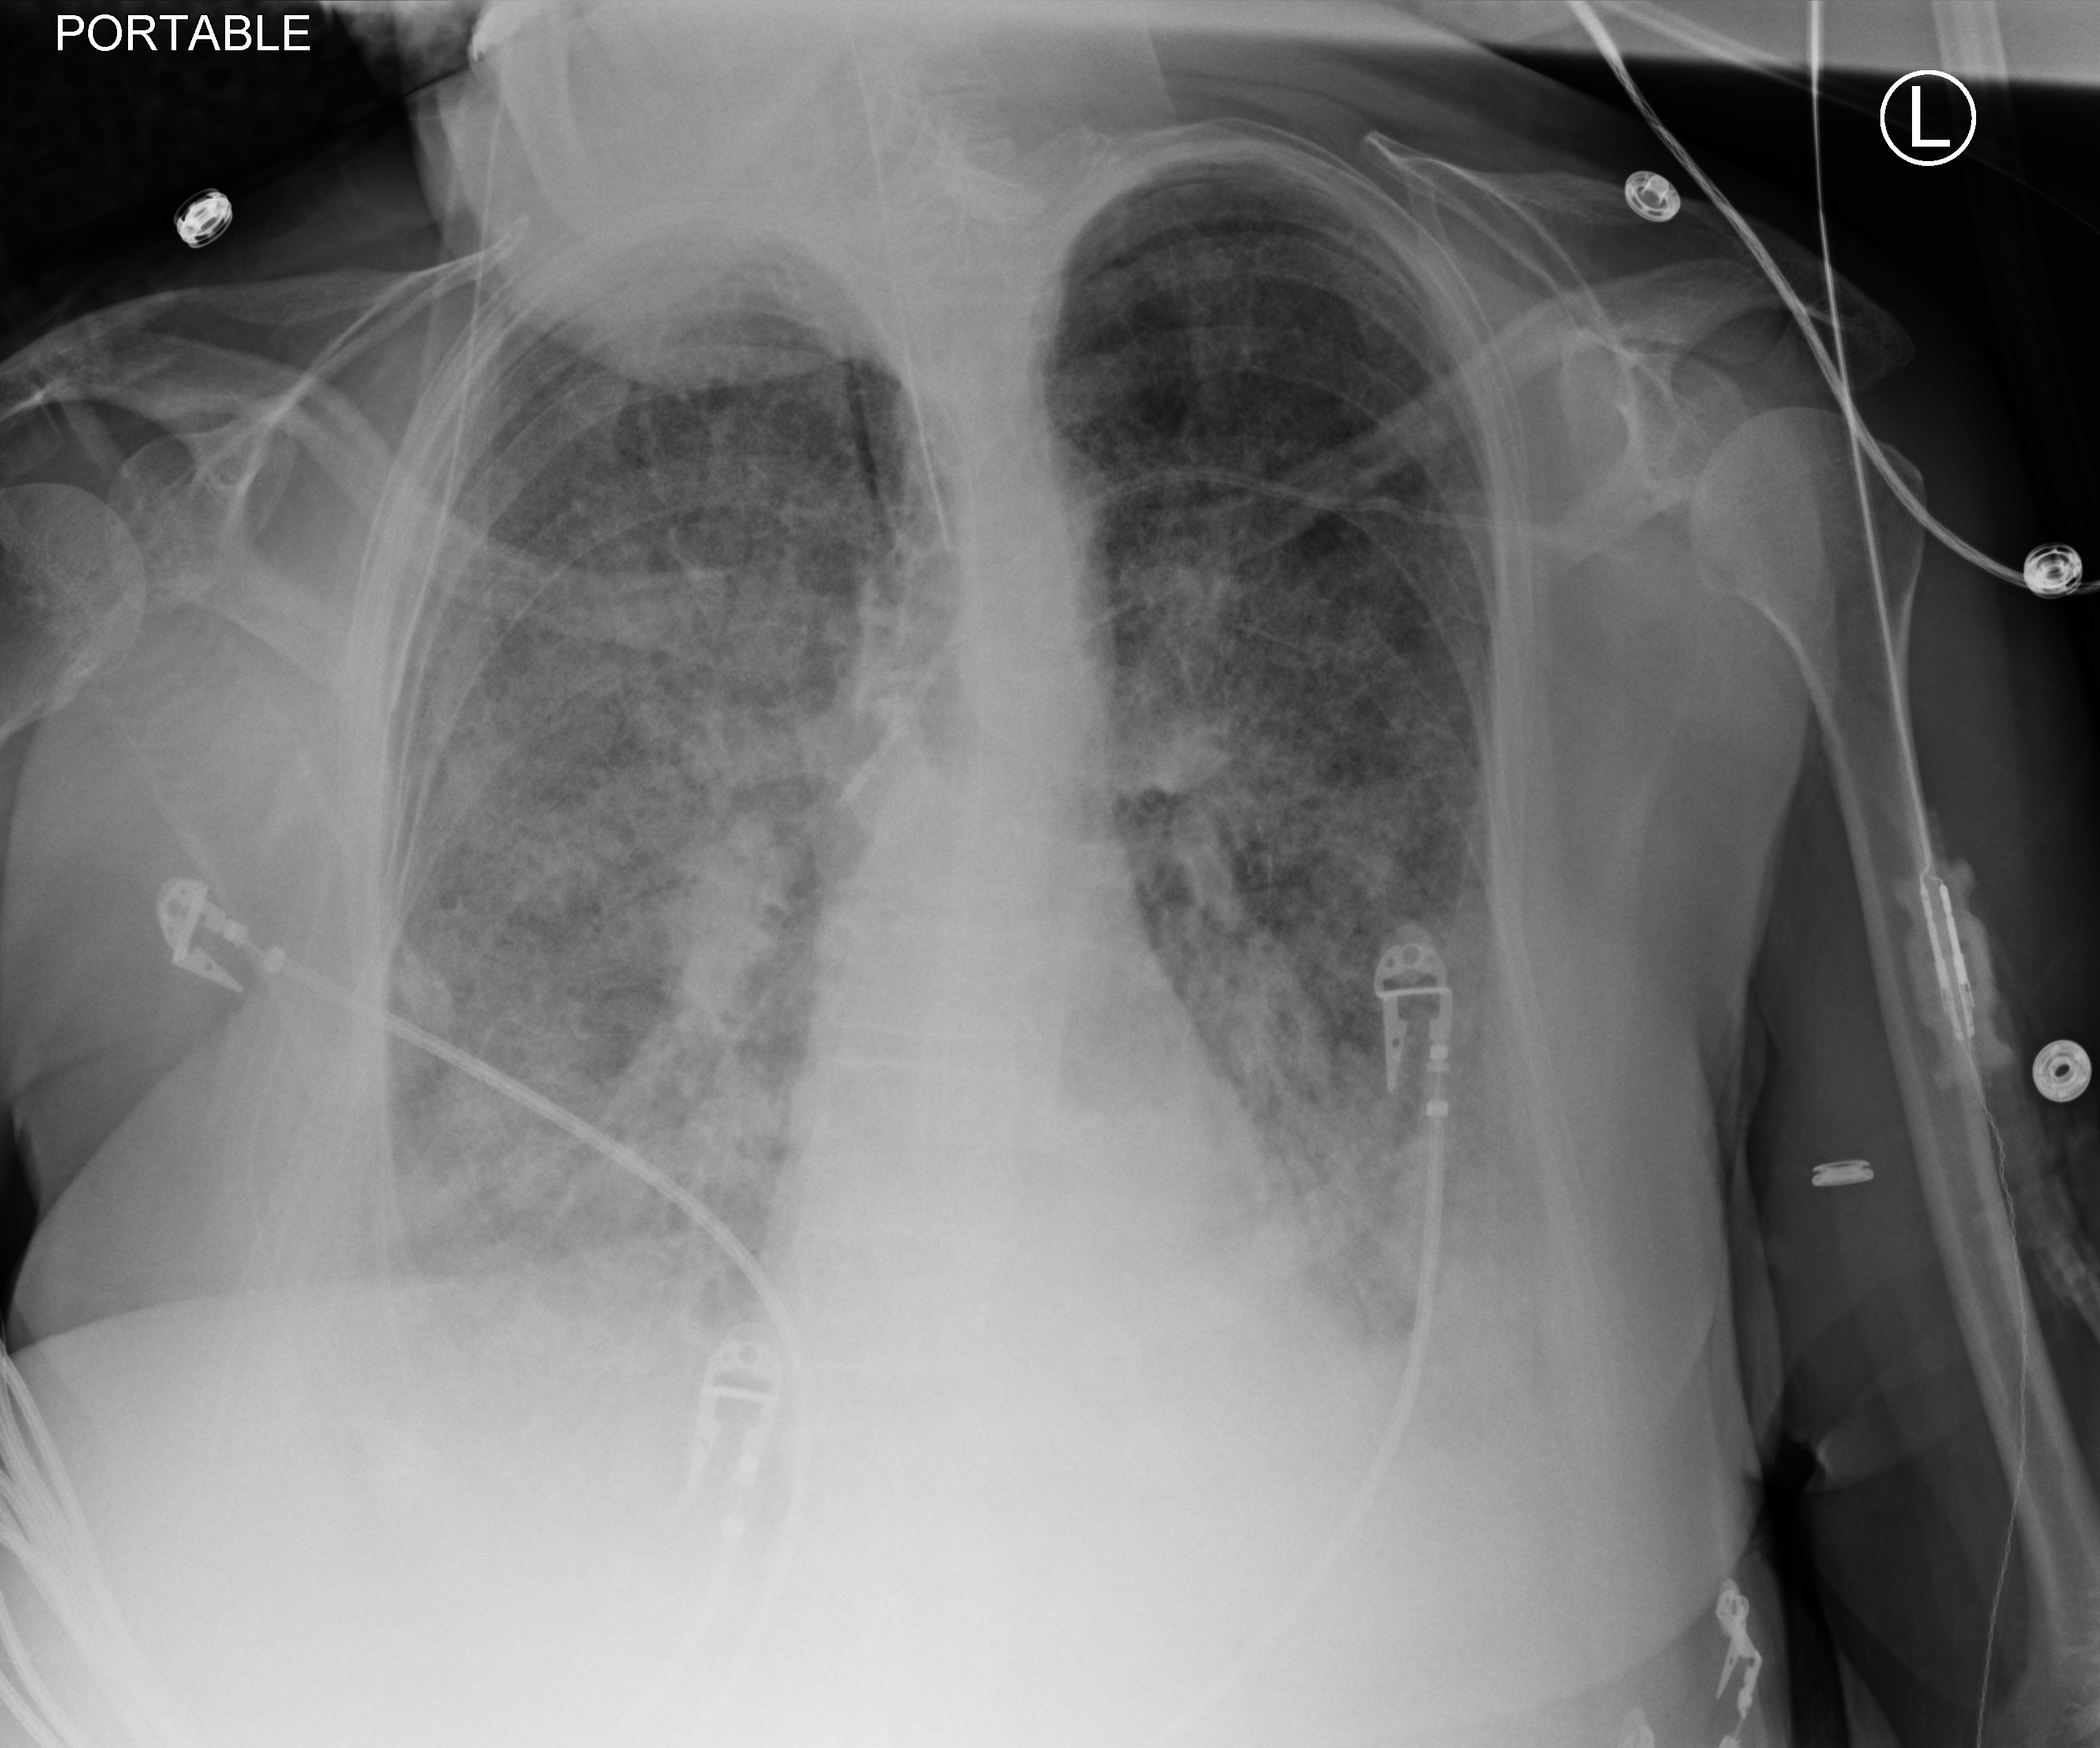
Chest X-ray, frontal view.
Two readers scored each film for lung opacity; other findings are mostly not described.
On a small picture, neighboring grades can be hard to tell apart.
Right lung: mixed opacity, mostly consolidation, involving over 75%. Left lung: one reader saw ground-glass opacity, involving over 75%; the other saw mixed opacity, mostly ground-glass, involving over 75%.